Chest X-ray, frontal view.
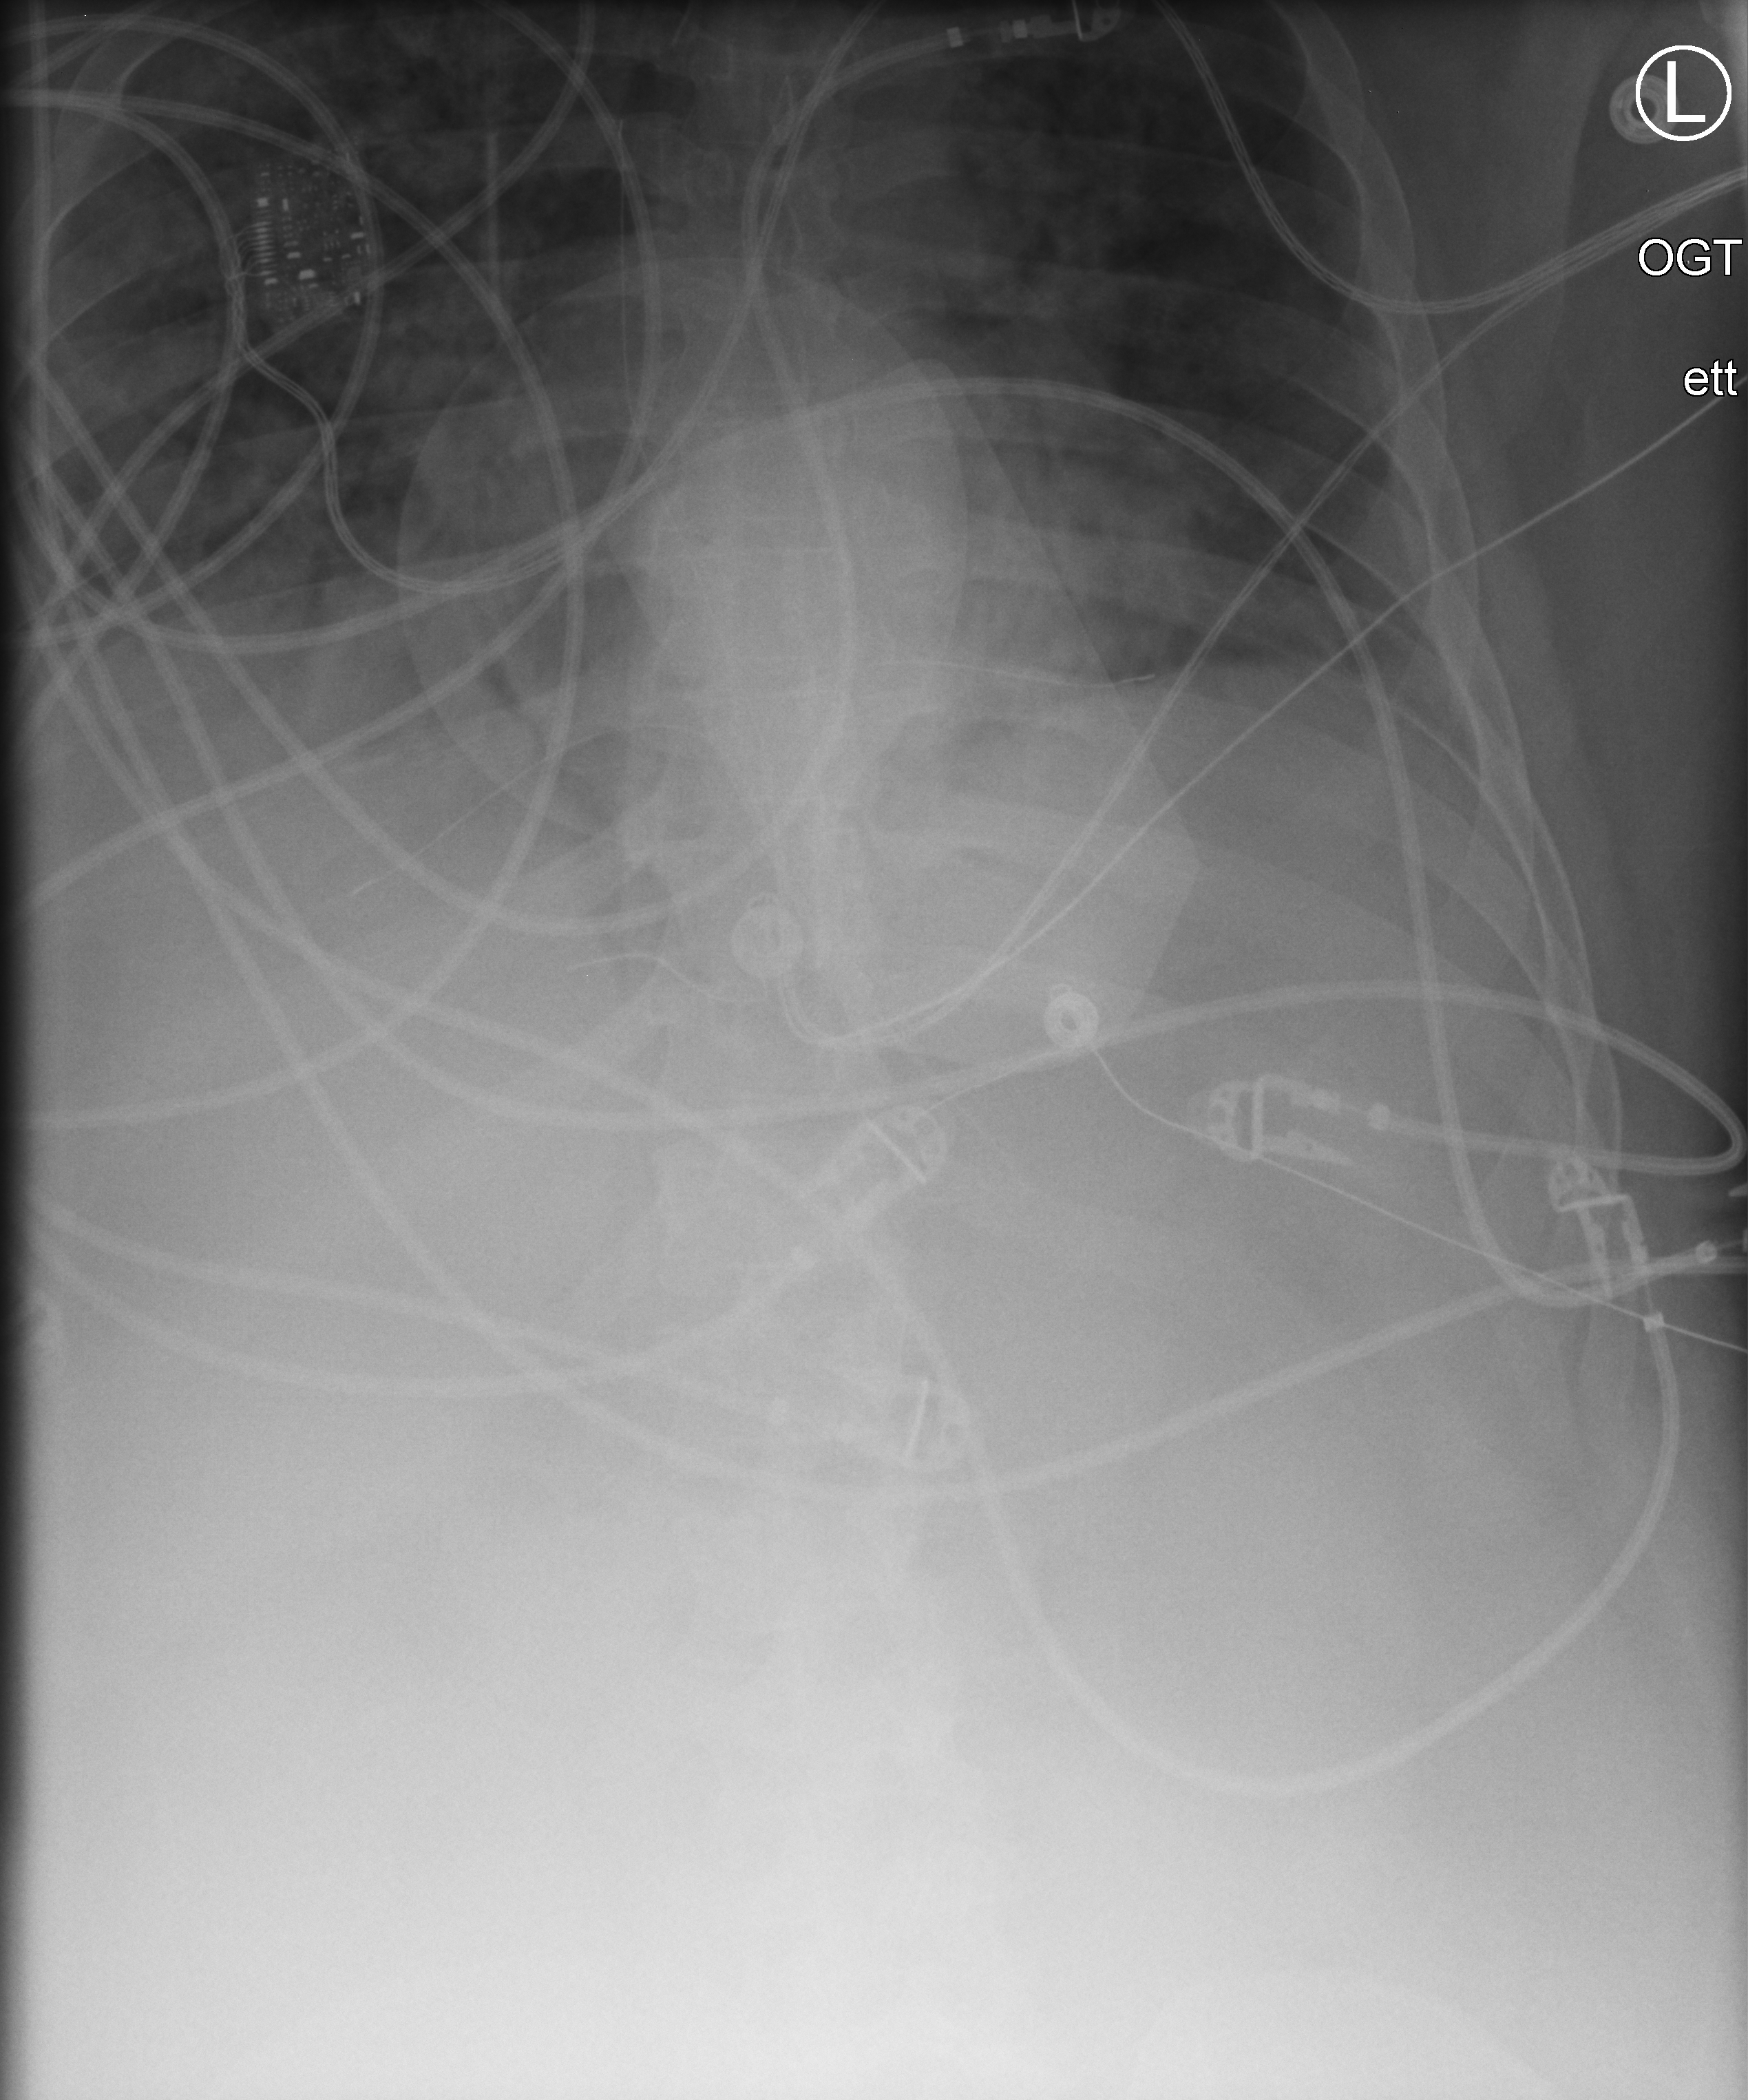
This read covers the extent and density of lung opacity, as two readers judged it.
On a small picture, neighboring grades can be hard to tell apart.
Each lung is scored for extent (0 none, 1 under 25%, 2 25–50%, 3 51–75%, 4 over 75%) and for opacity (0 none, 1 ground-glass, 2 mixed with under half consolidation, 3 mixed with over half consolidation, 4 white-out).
Reader 1: extent right 4, left 4 (total 8); opacity right 1, left 1 (total 2).
Reader 2: extent right 4, left 4 (total 8); opacity right 2, left 2 (total 4).